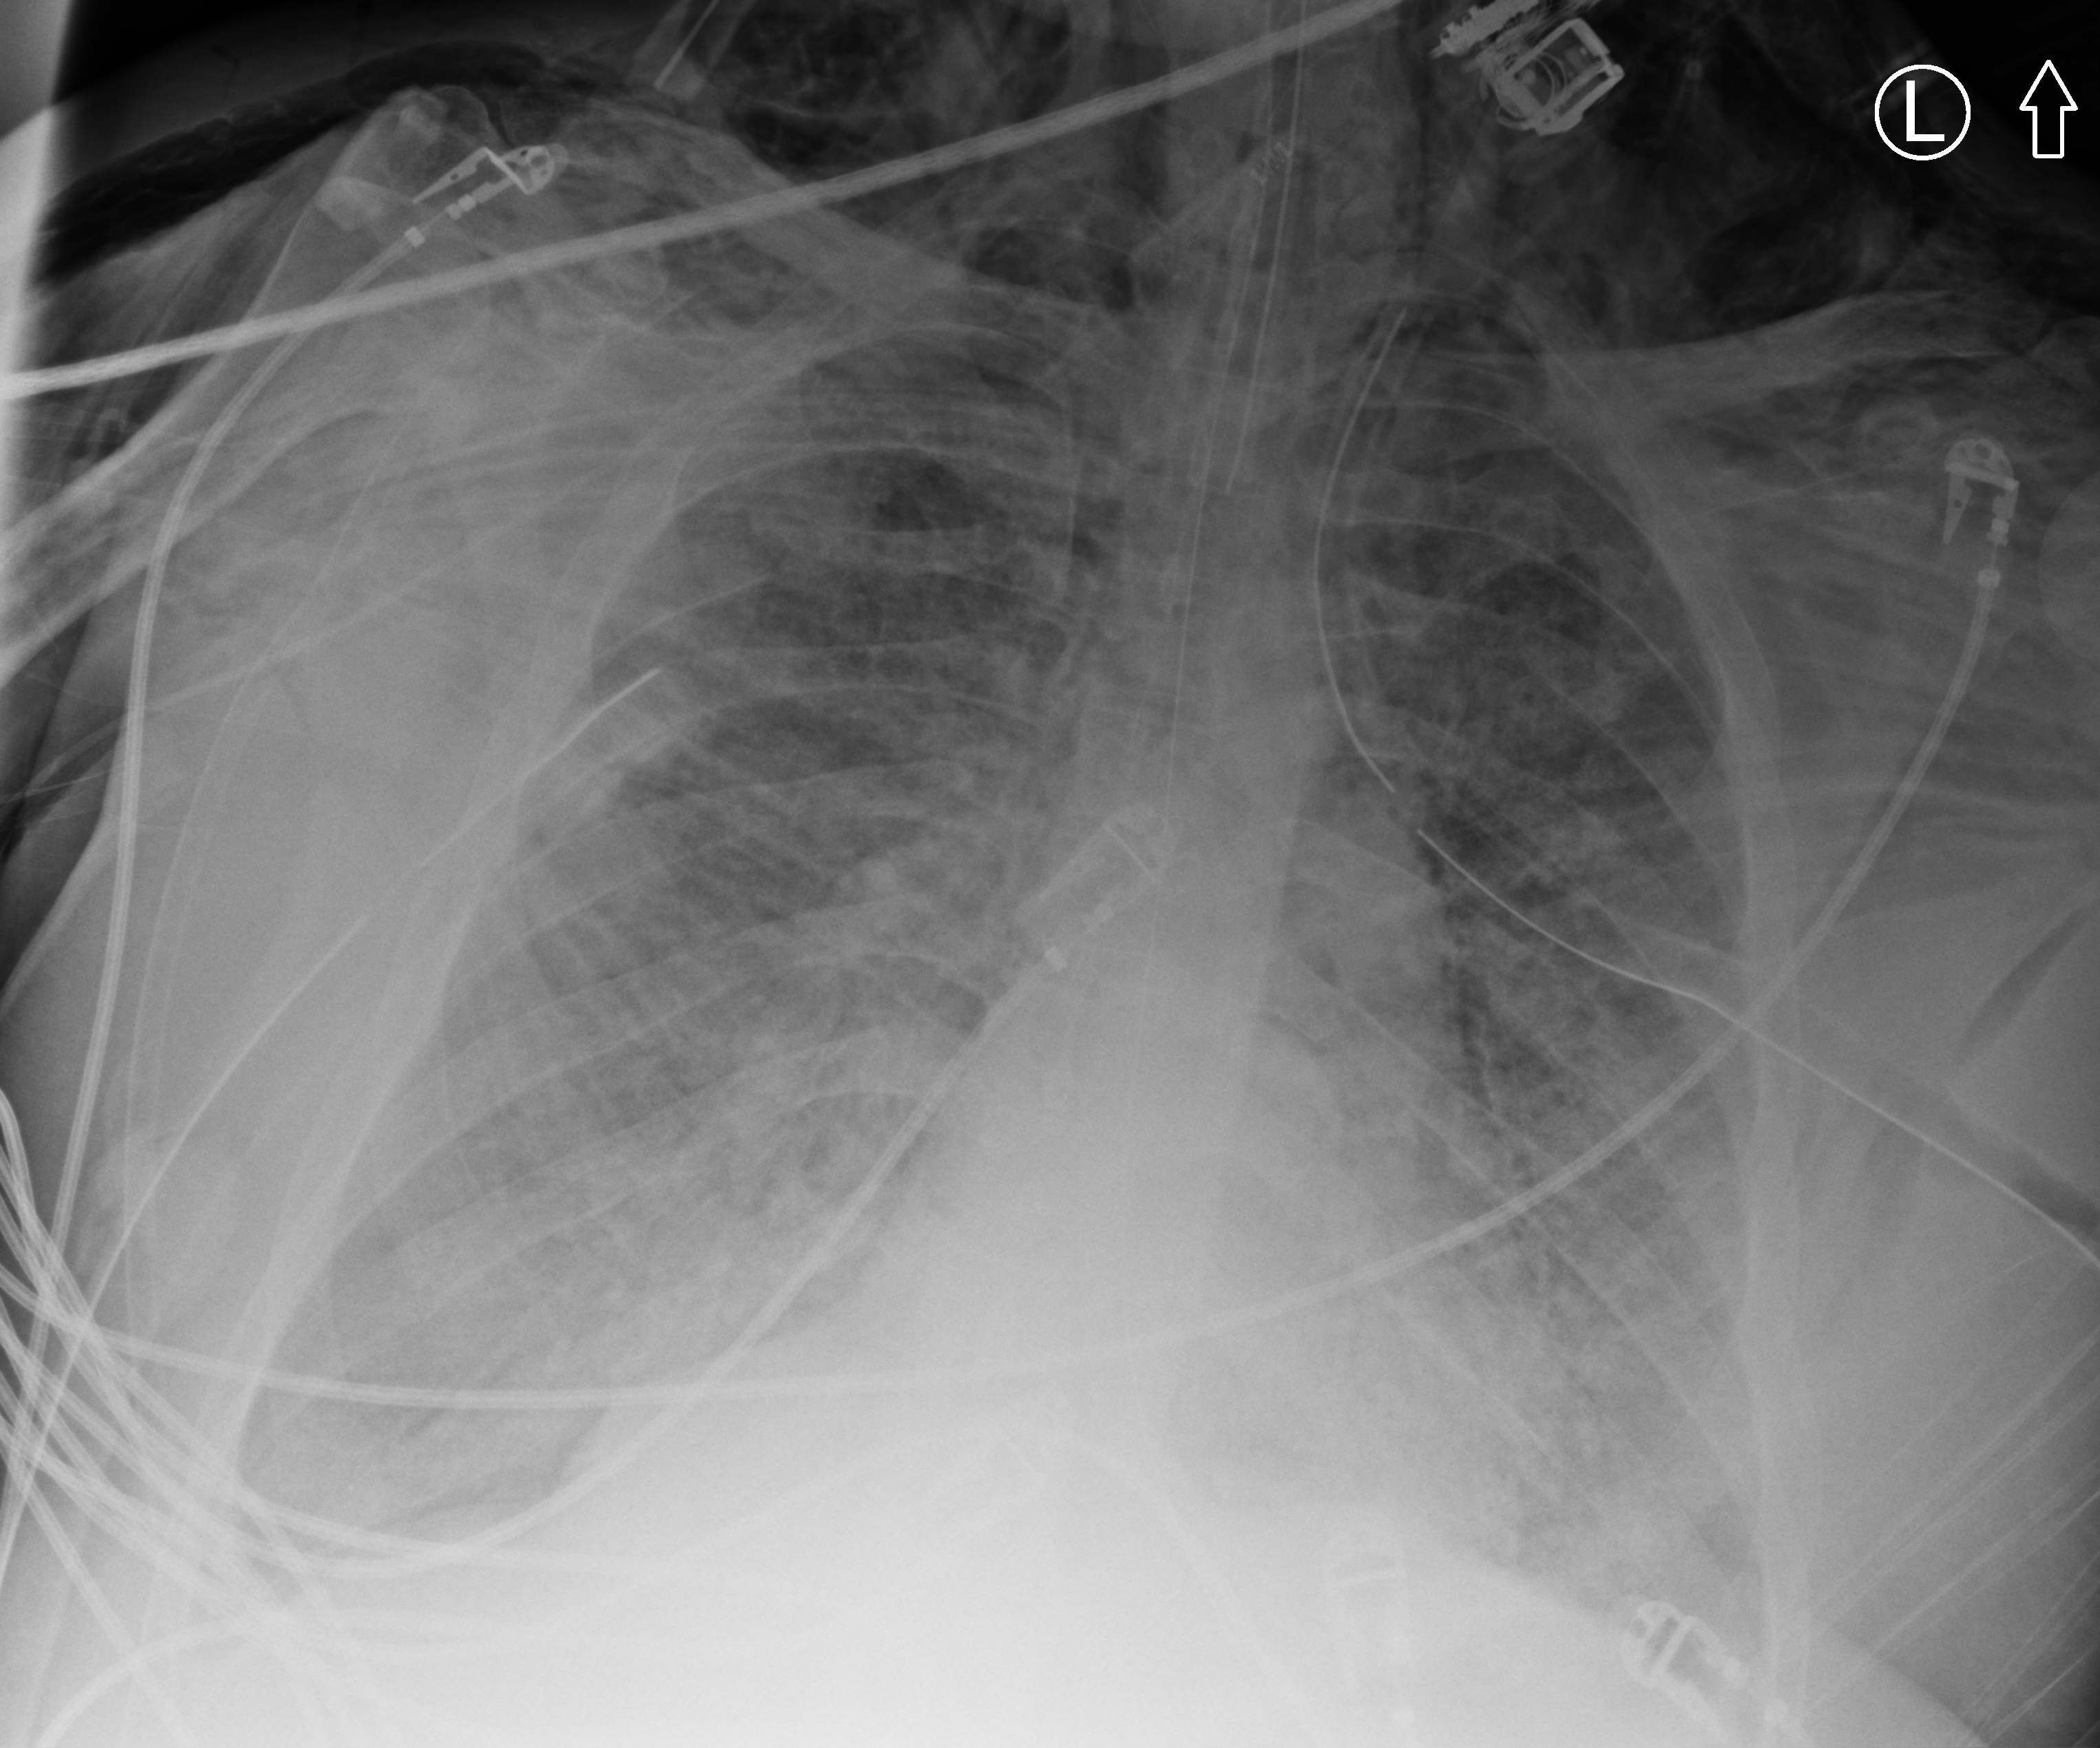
Chest X-ray, frontal view.
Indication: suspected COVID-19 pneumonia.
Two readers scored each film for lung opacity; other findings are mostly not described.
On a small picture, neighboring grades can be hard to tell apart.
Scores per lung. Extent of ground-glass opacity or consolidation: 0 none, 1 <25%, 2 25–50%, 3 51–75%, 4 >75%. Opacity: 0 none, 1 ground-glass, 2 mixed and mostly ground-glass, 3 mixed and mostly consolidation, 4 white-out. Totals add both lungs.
{"reads": [{"right_extent": 4, "right_opacity": 3, "left_extent": 4, "left_opacity": 3}, {"right_extent": 4, "right_opacity": 2, "left_extent": 4, "left_opacity": 2}]}